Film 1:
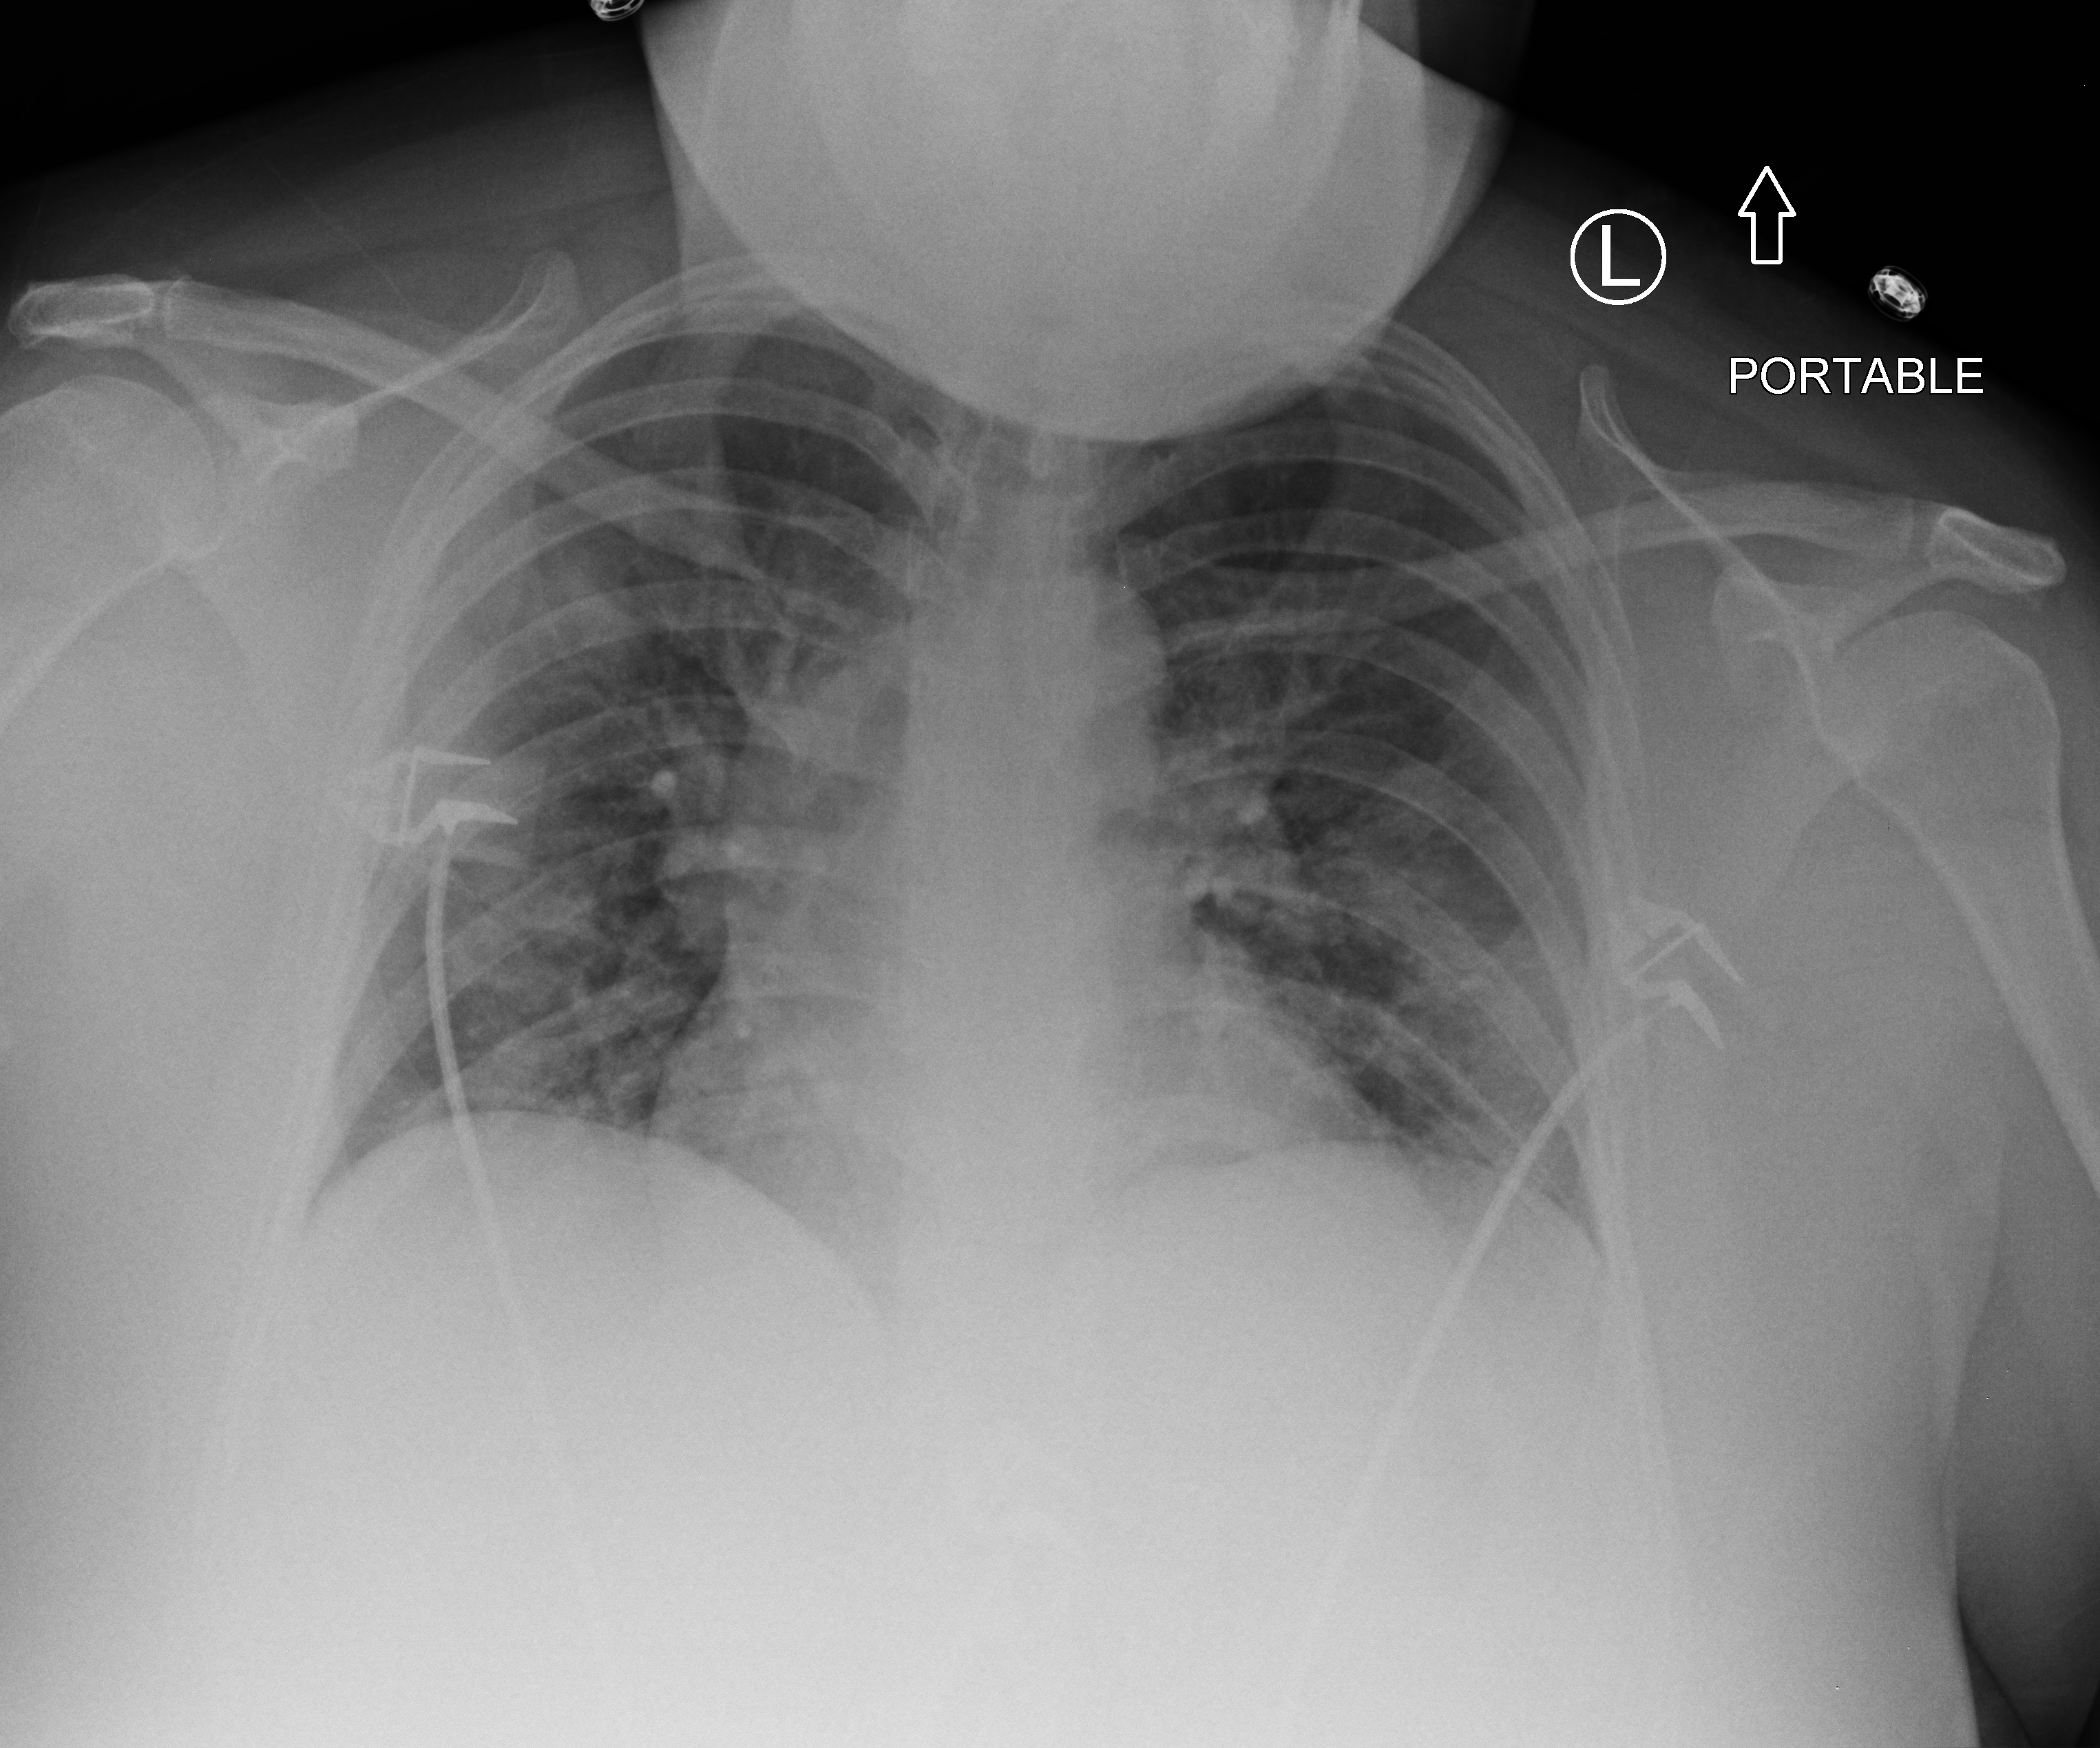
Frontal chest radiograph.
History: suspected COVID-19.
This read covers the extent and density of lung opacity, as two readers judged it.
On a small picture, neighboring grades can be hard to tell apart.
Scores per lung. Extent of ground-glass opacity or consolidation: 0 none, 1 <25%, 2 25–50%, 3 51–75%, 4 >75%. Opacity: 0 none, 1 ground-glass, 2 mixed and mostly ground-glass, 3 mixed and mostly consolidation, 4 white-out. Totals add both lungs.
Reader 1: extent right 3, left 2 (total 5); opacity right 1, left 1 (total 2).
Reader 2: extent right 3, left 3 (total 6); opacity right 2, left 2 (total 4).
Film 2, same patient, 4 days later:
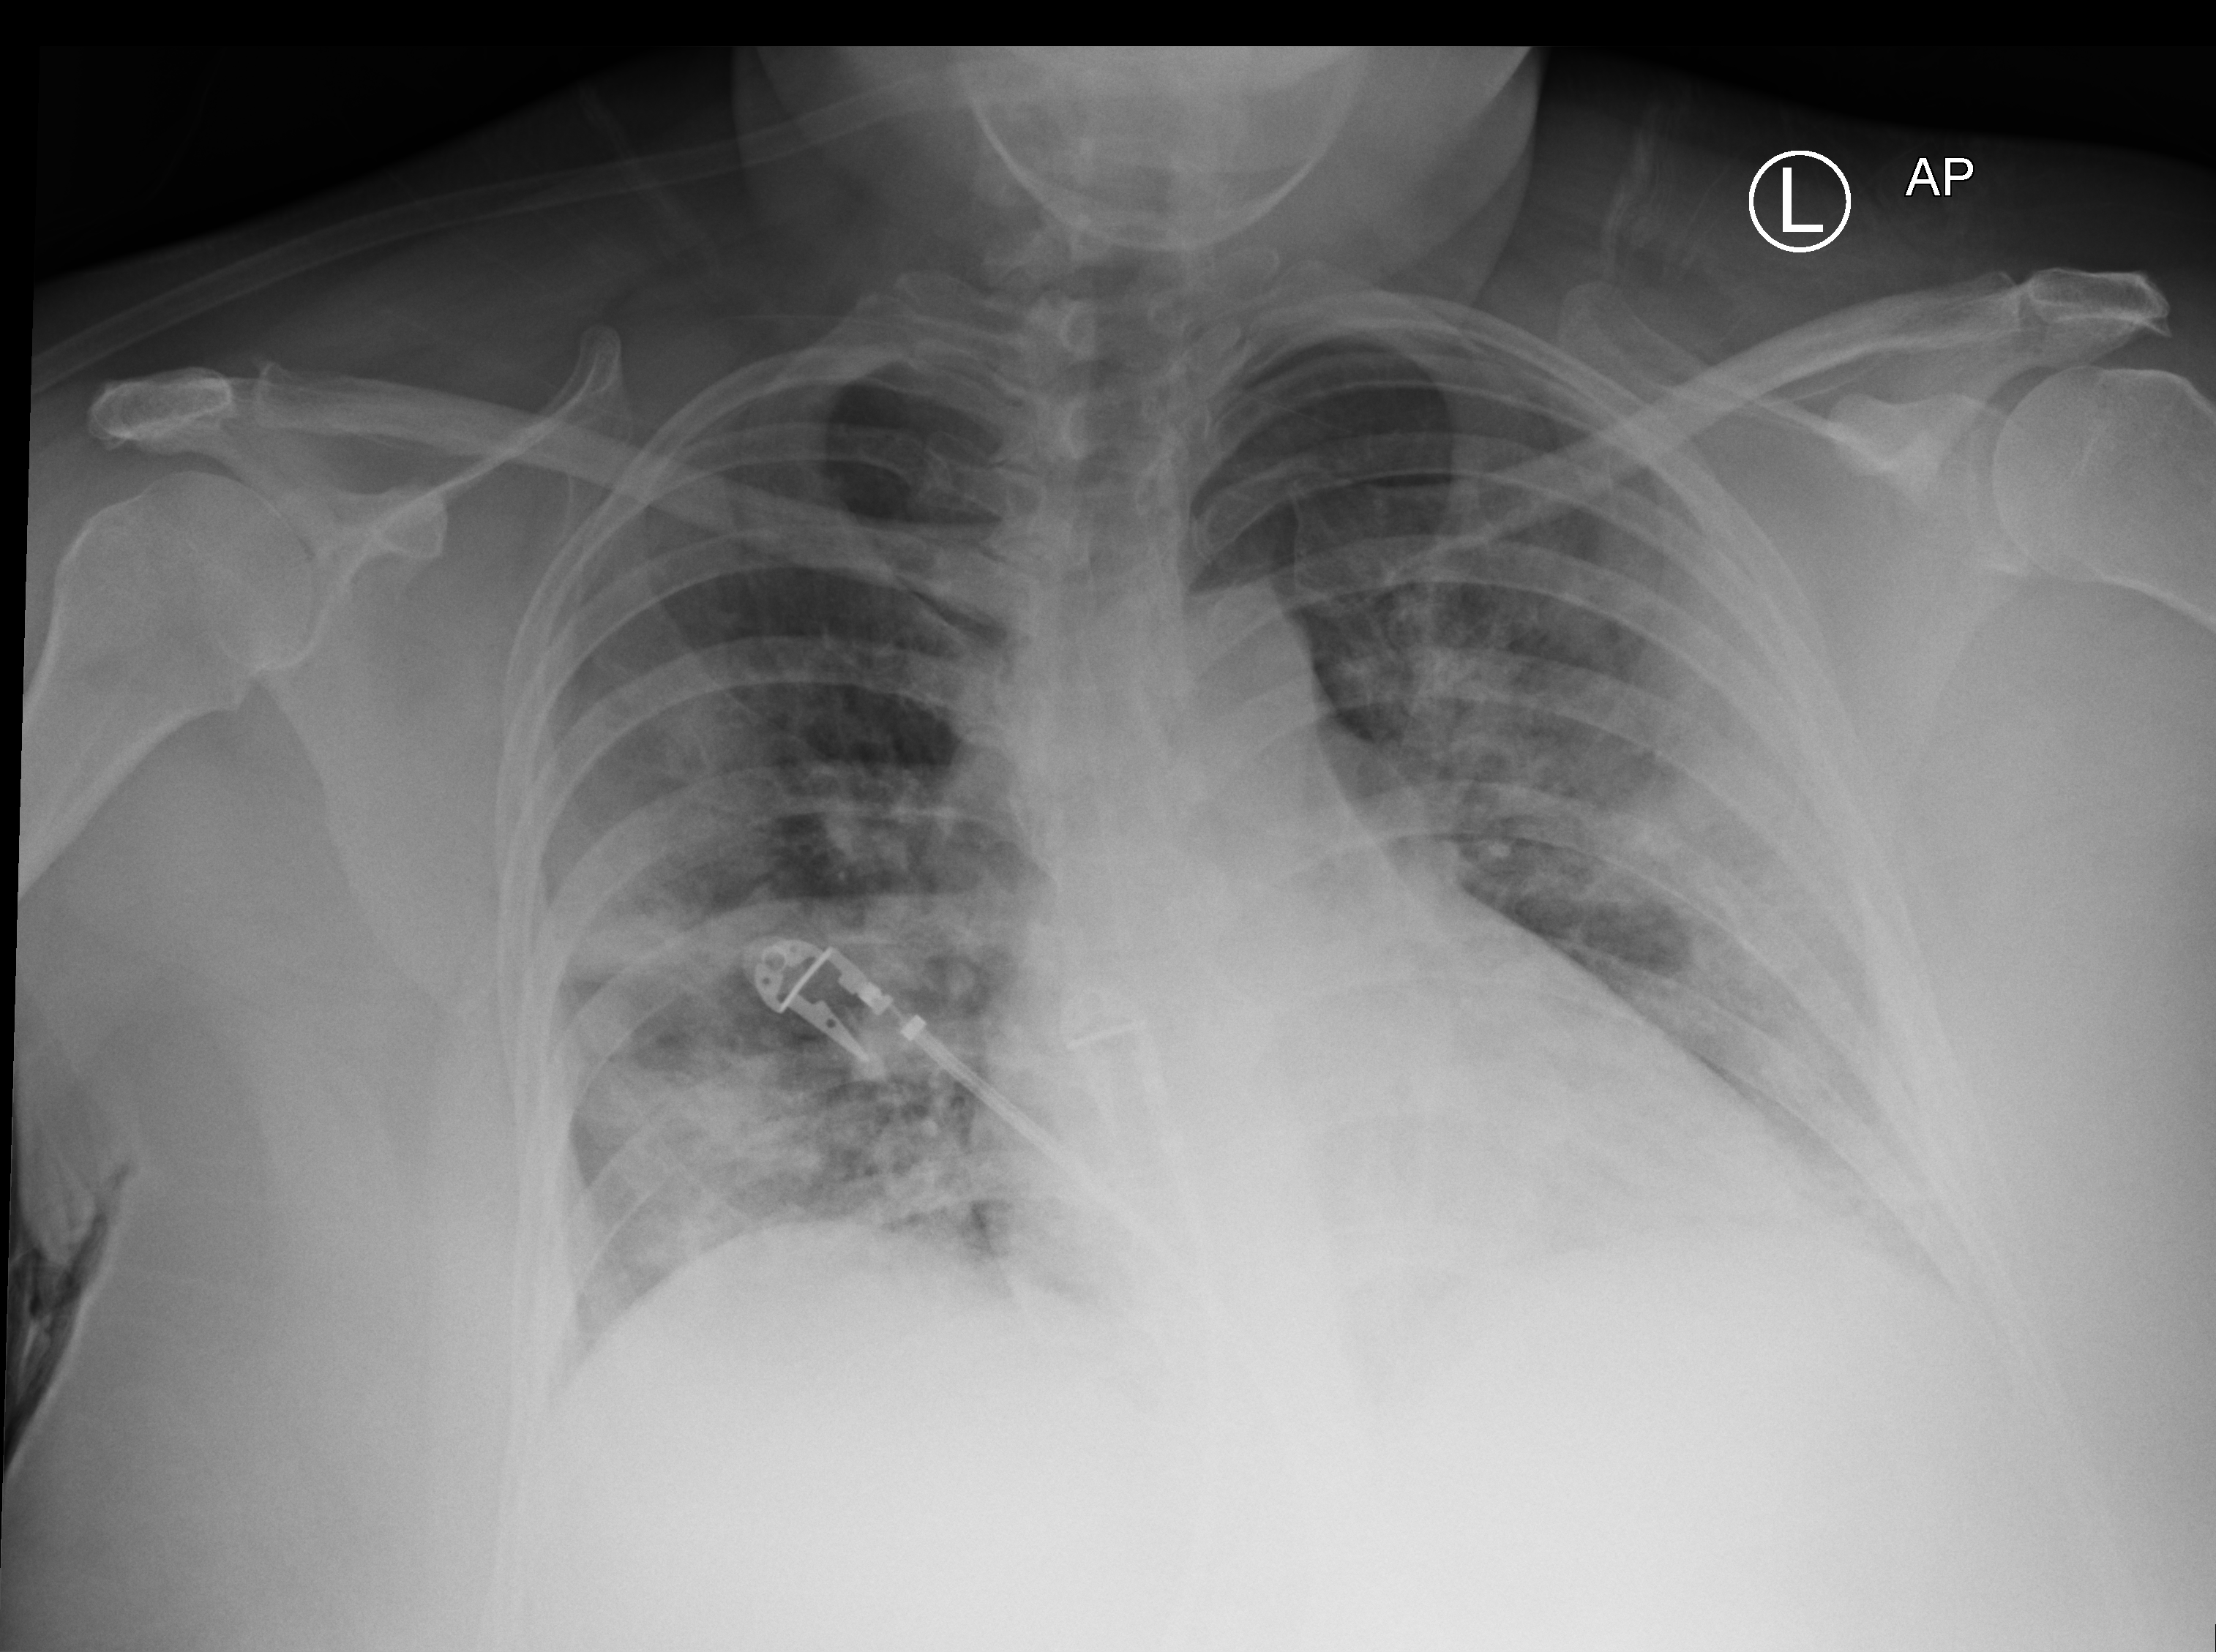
Reader 1: extent right 3, left 3 (total 6); opacity right 3, left 2 (total 5).
Reader 2: extent right 3, left 3 (total 6); opacity right 3, left 3 (total 6).
Mean total extent rose from 5.5 of 8 on the first film to 6 on the last.